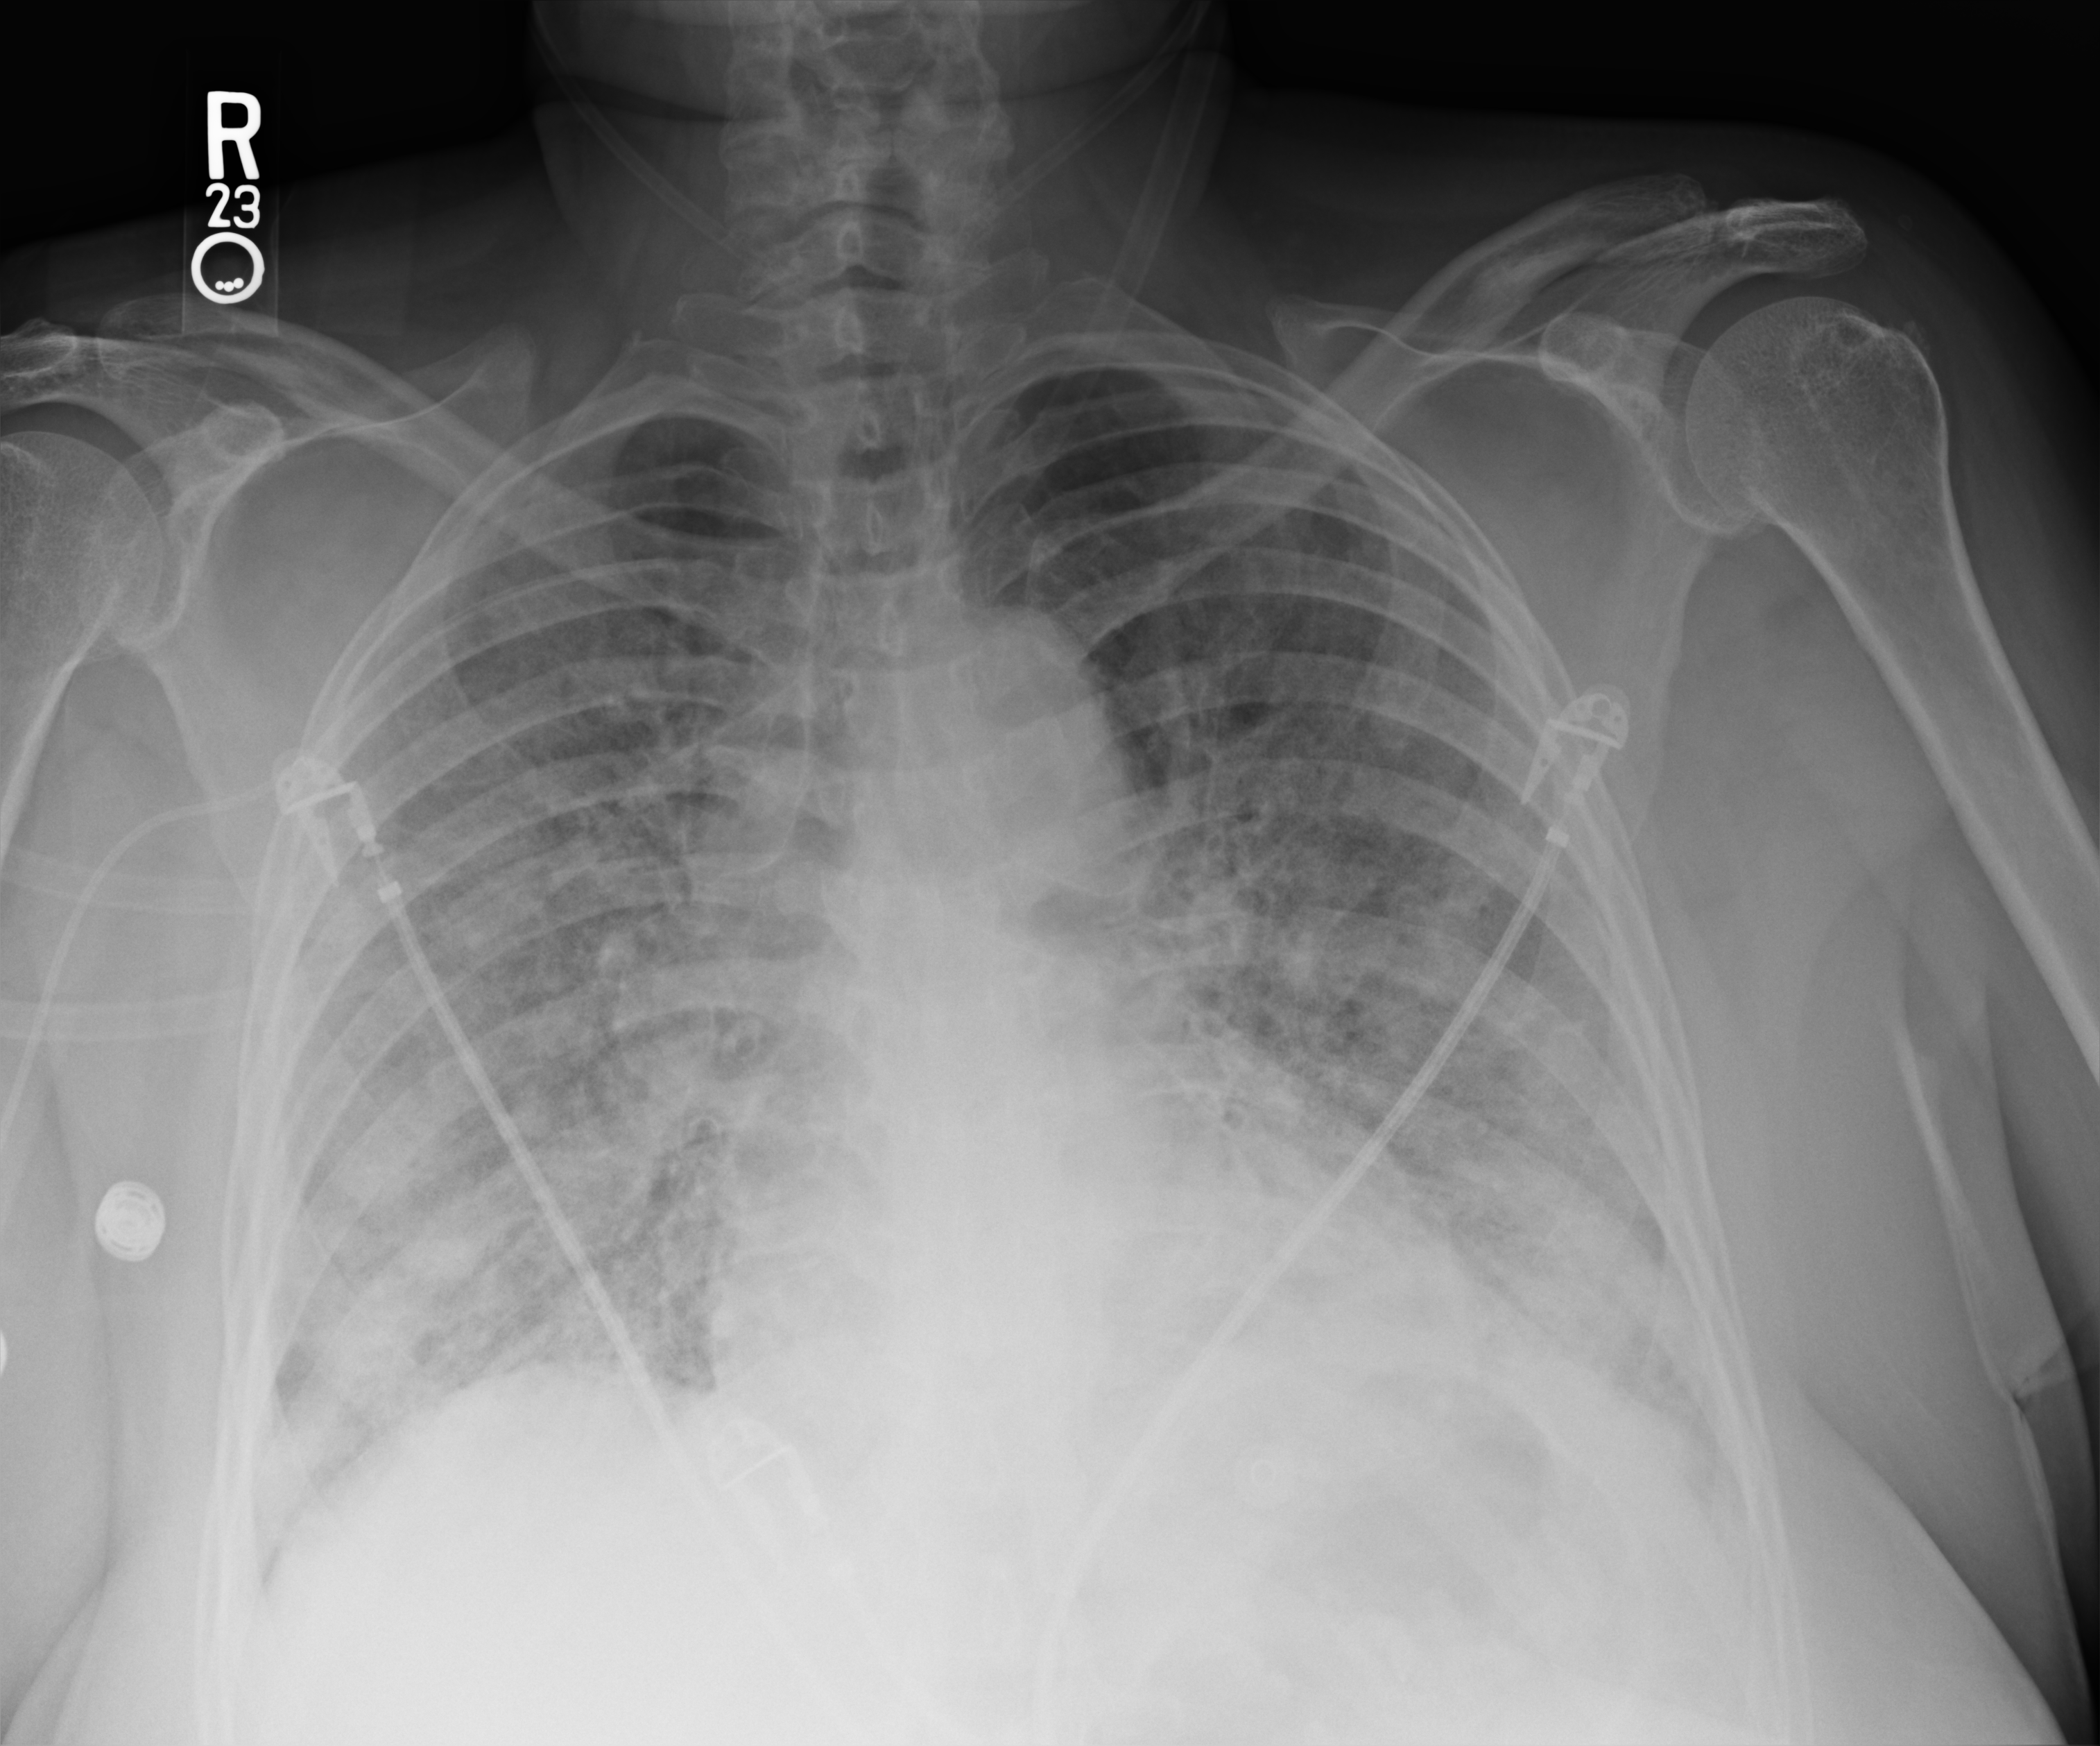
Frontal chest radiograph.
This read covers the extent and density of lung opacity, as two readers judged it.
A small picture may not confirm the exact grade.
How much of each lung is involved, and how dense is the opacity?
Right lung: mixed opacity, mostly consolidation, involving 51–100% (readers differ). Left lung: mixed opacity, mostly consolidation, involving 51–100% (readers differ).